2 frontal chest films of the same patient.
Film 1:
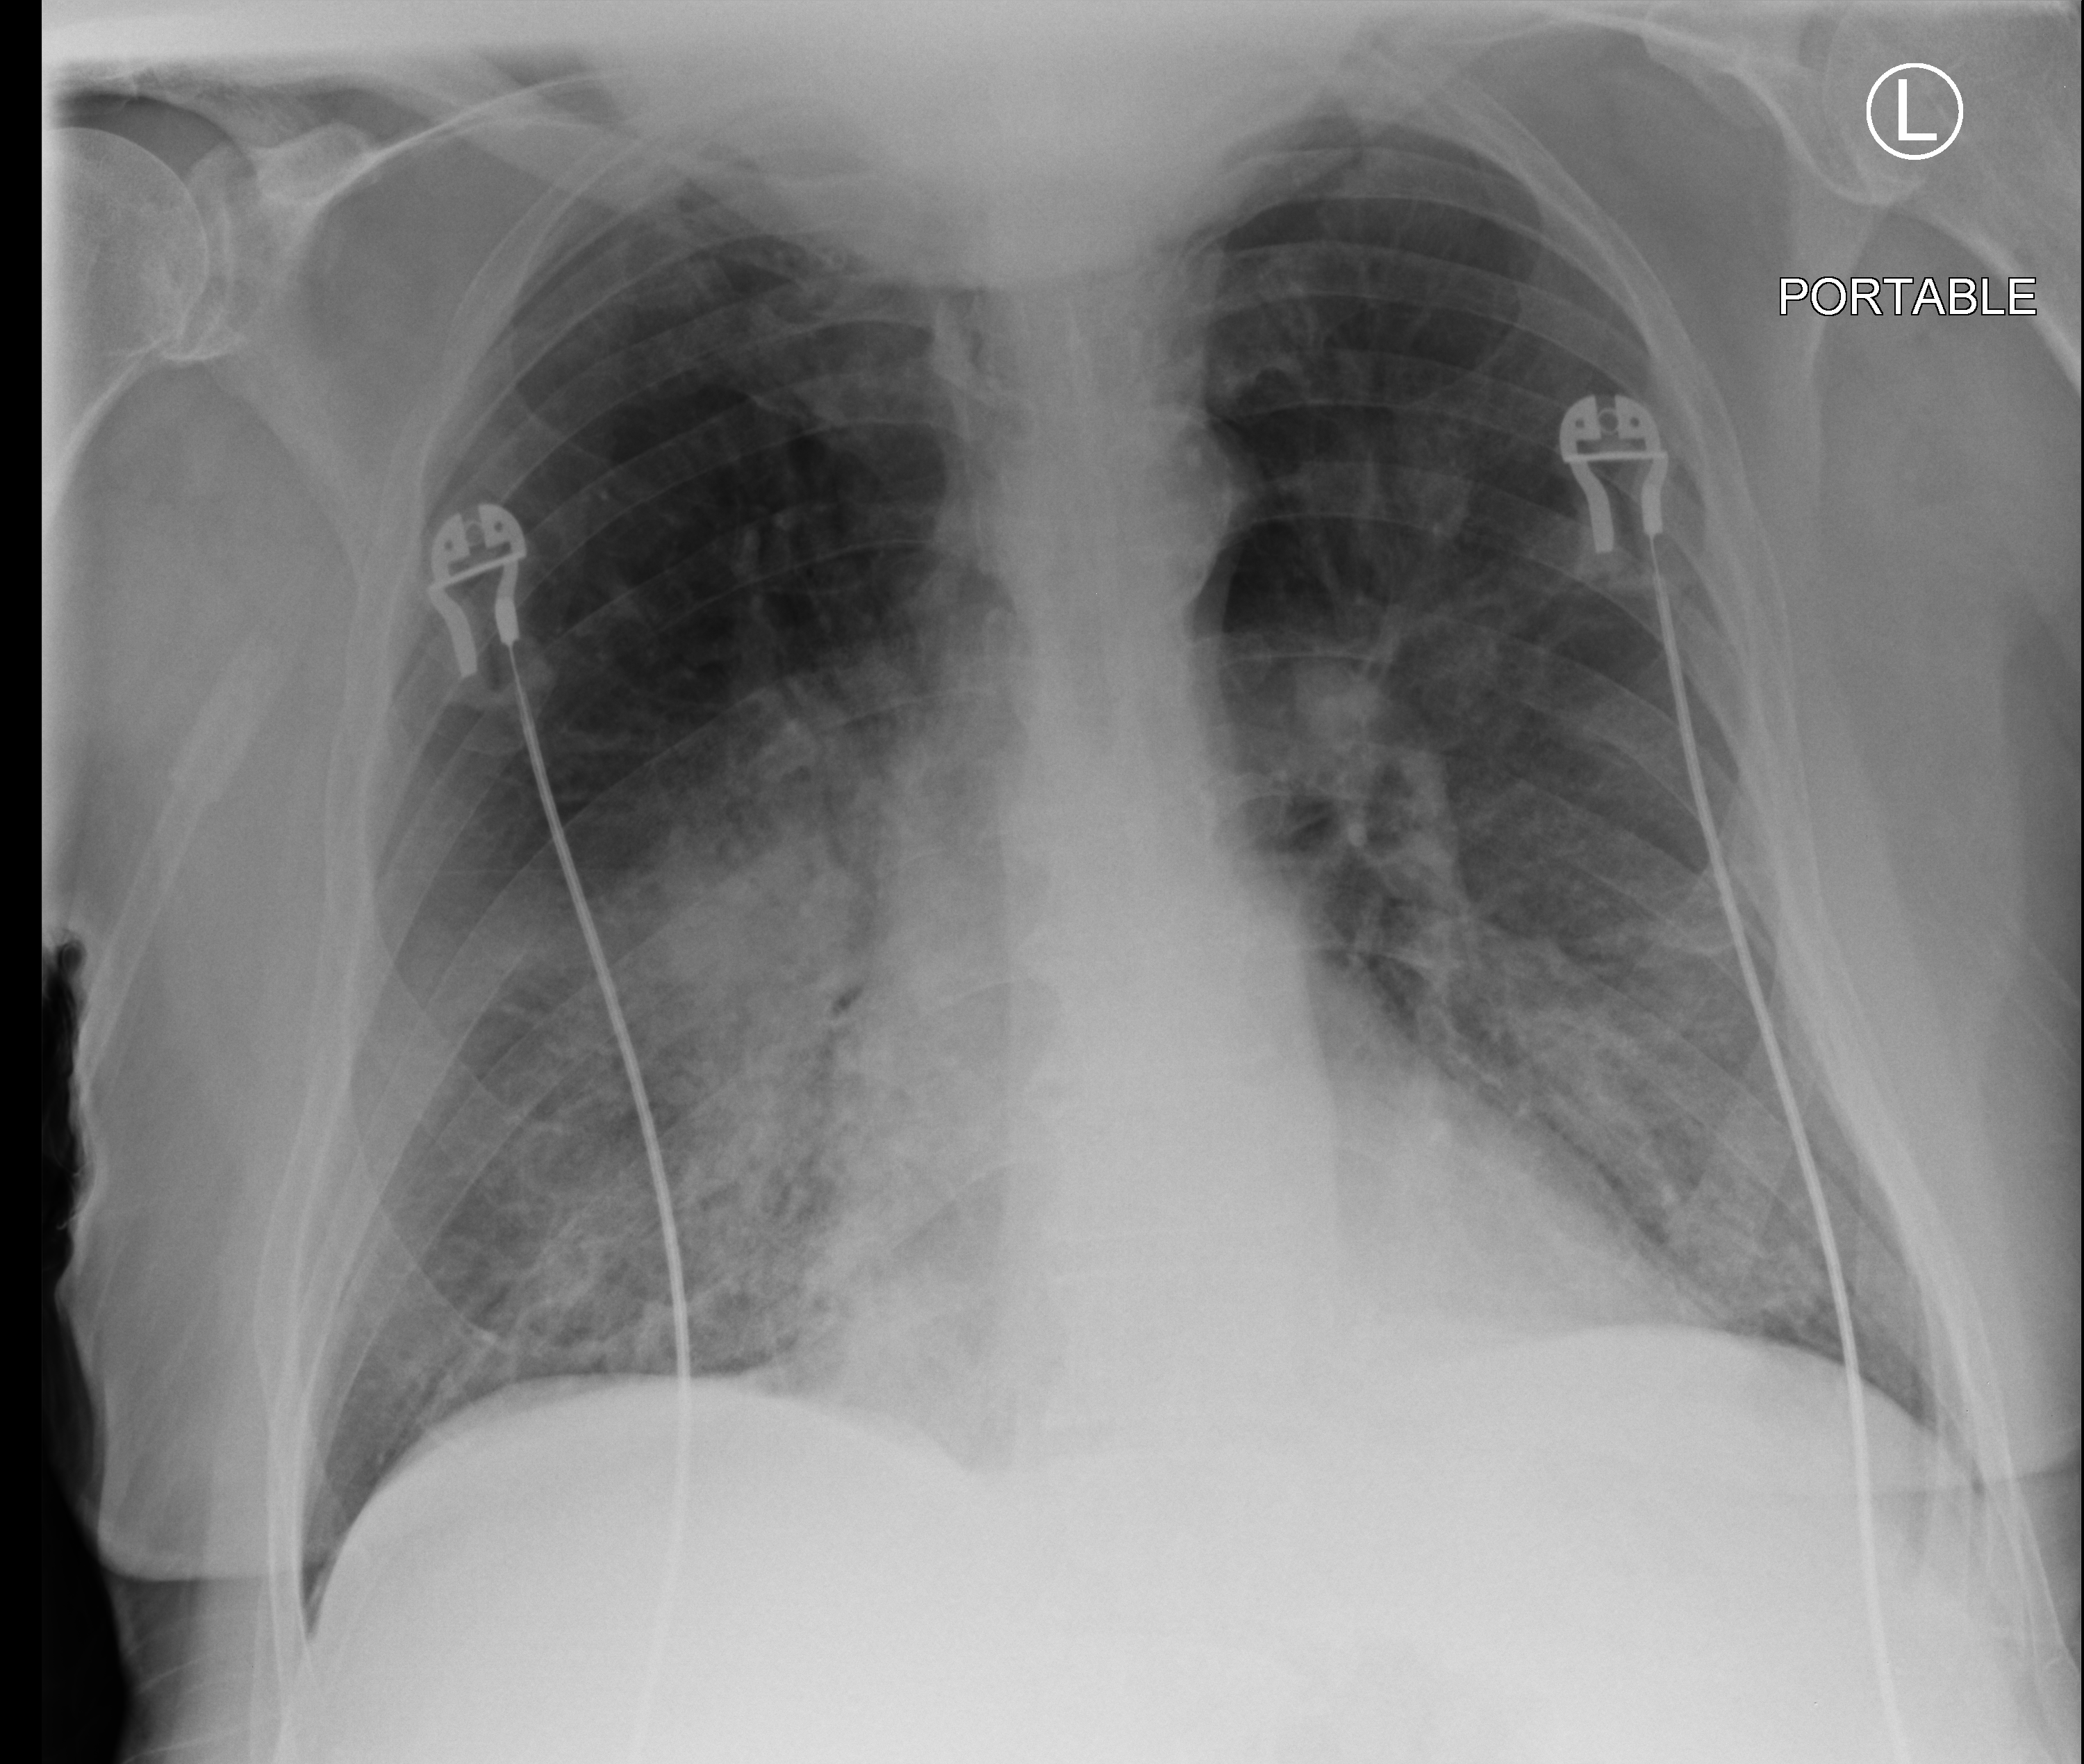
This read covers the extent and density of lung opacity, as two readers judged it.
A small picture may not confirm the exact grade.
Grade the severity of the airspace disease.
Right lung: mixed opacity, mostly ground-glass, involving 51–75%. Left lung: ground-glass opacity, involving 25–50%.
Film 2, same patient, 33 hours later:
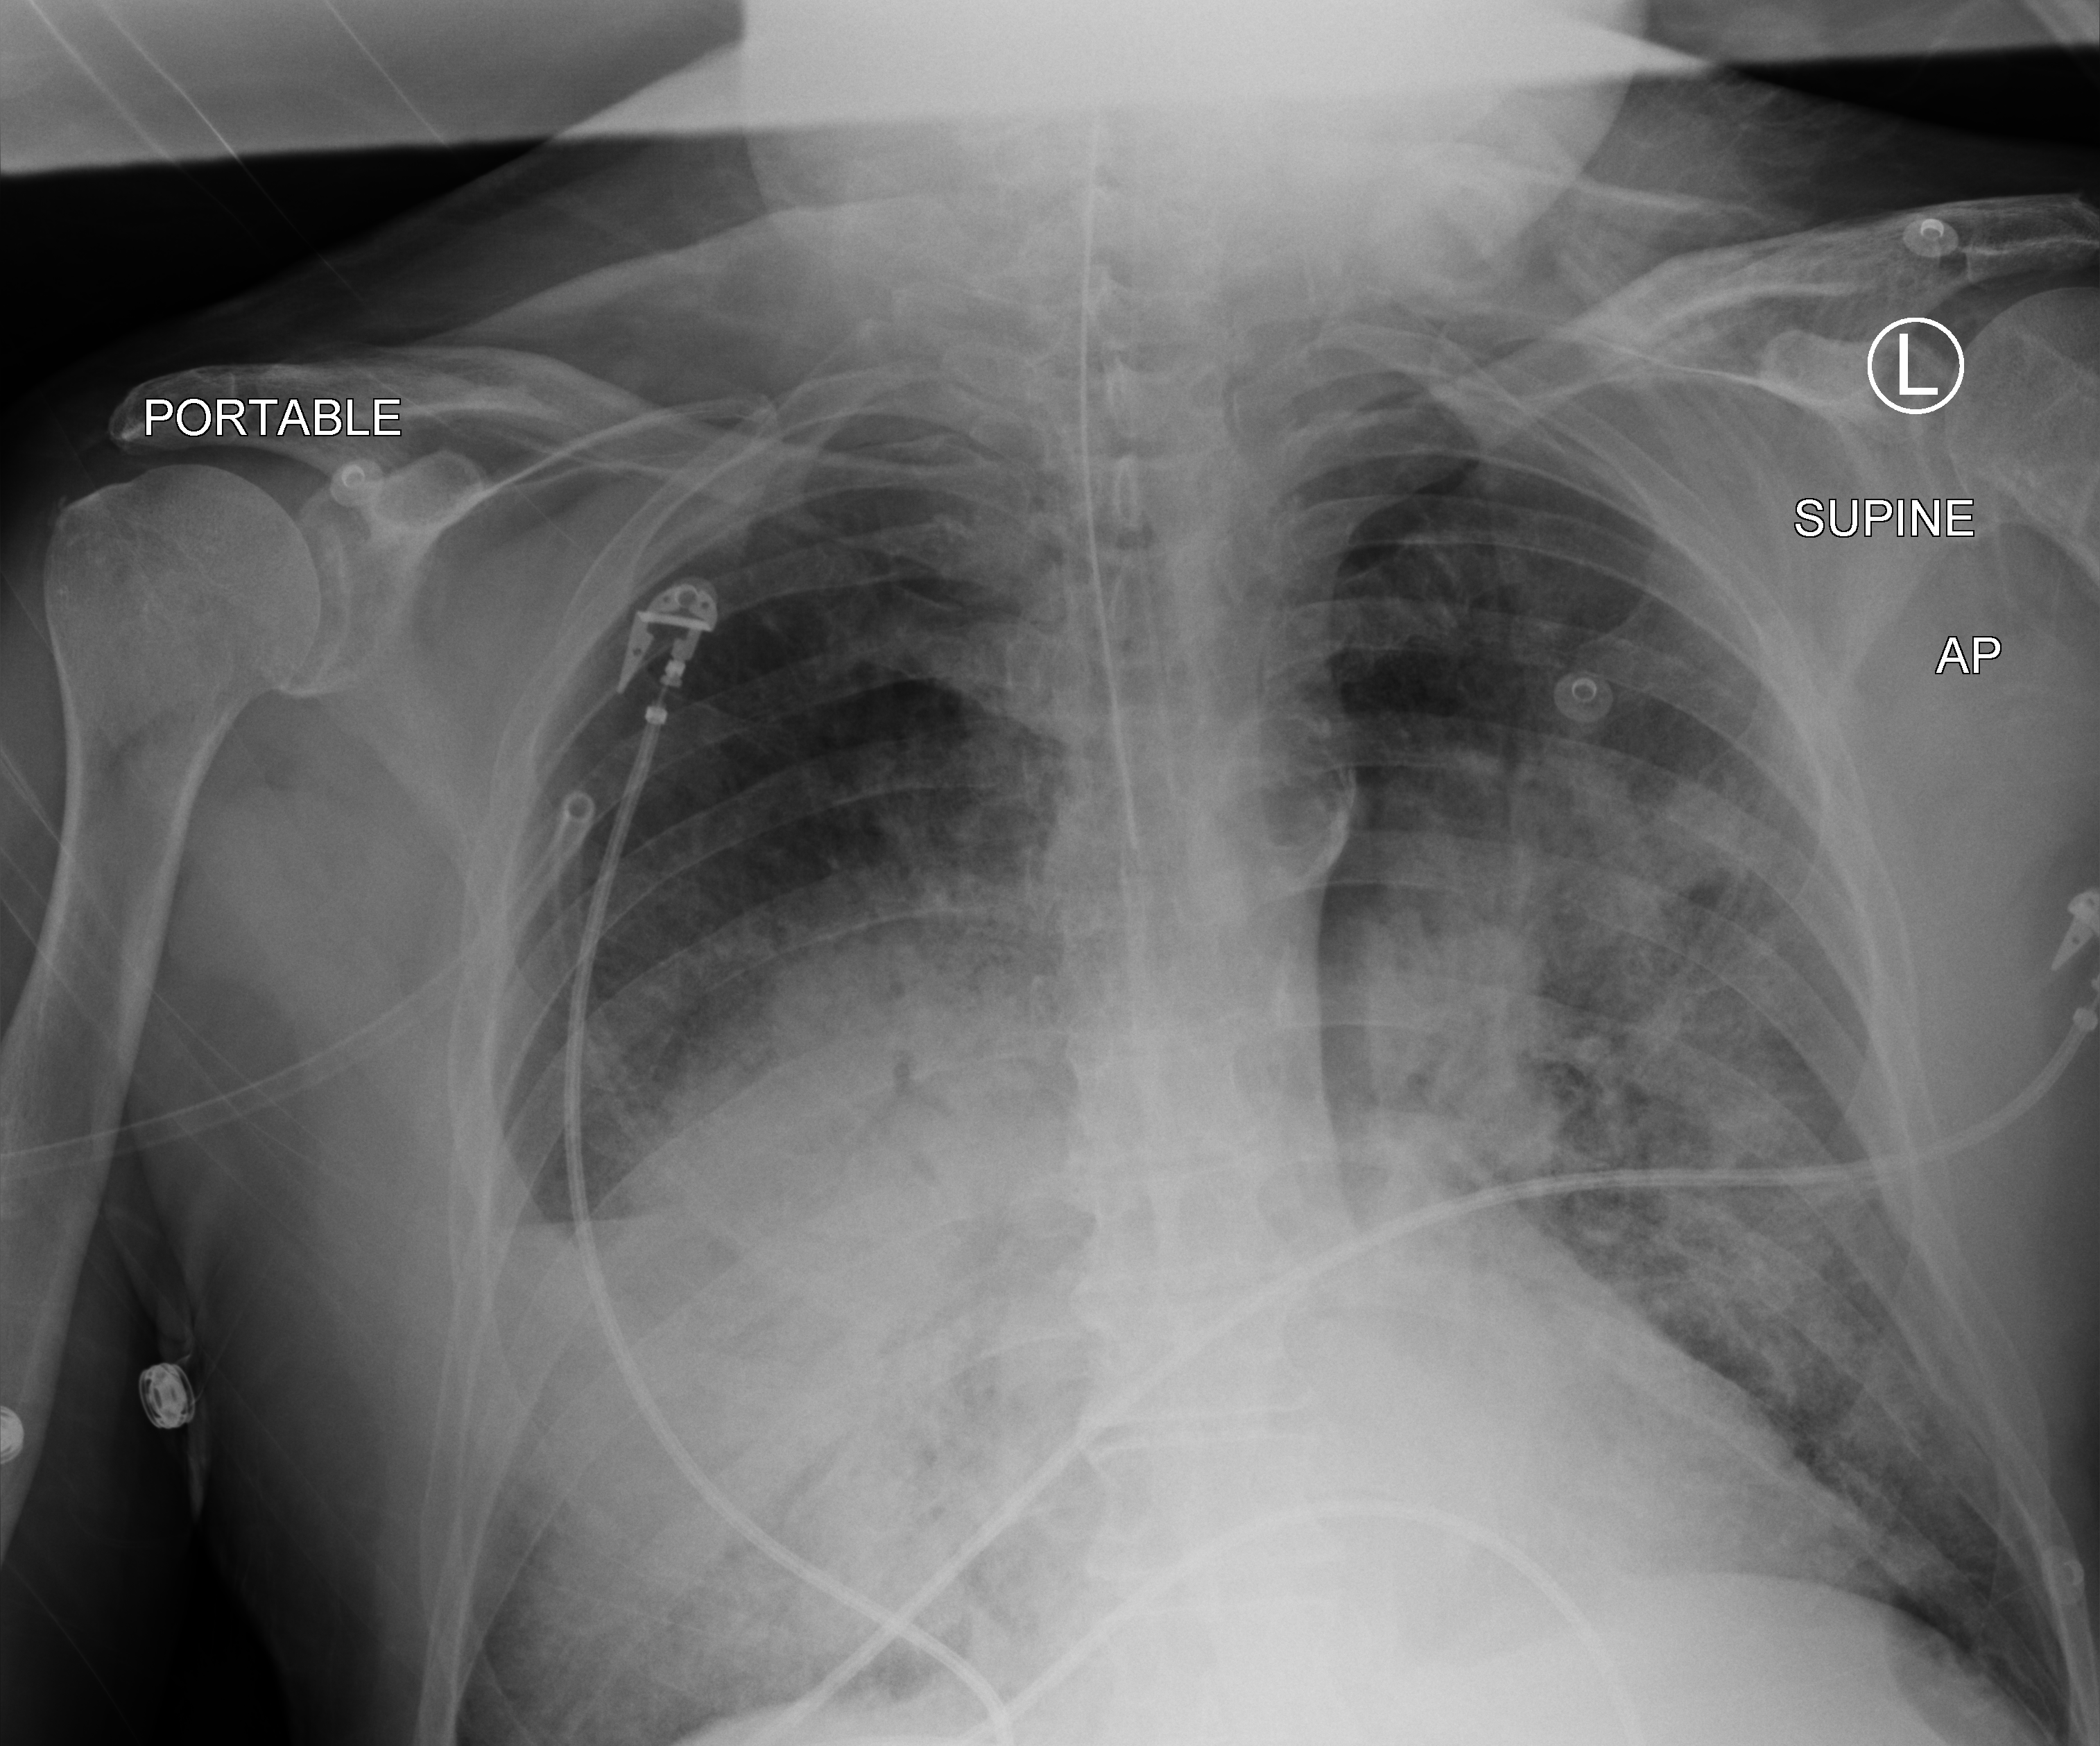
Right lung: mixed opacity, mostly consolidation, involving 51–75%. Left lung: mixed opacity, mostly ground-glass, involving 51–75%.
Mean total extent rose from 5 of 8 on the first film to 6 on the last.